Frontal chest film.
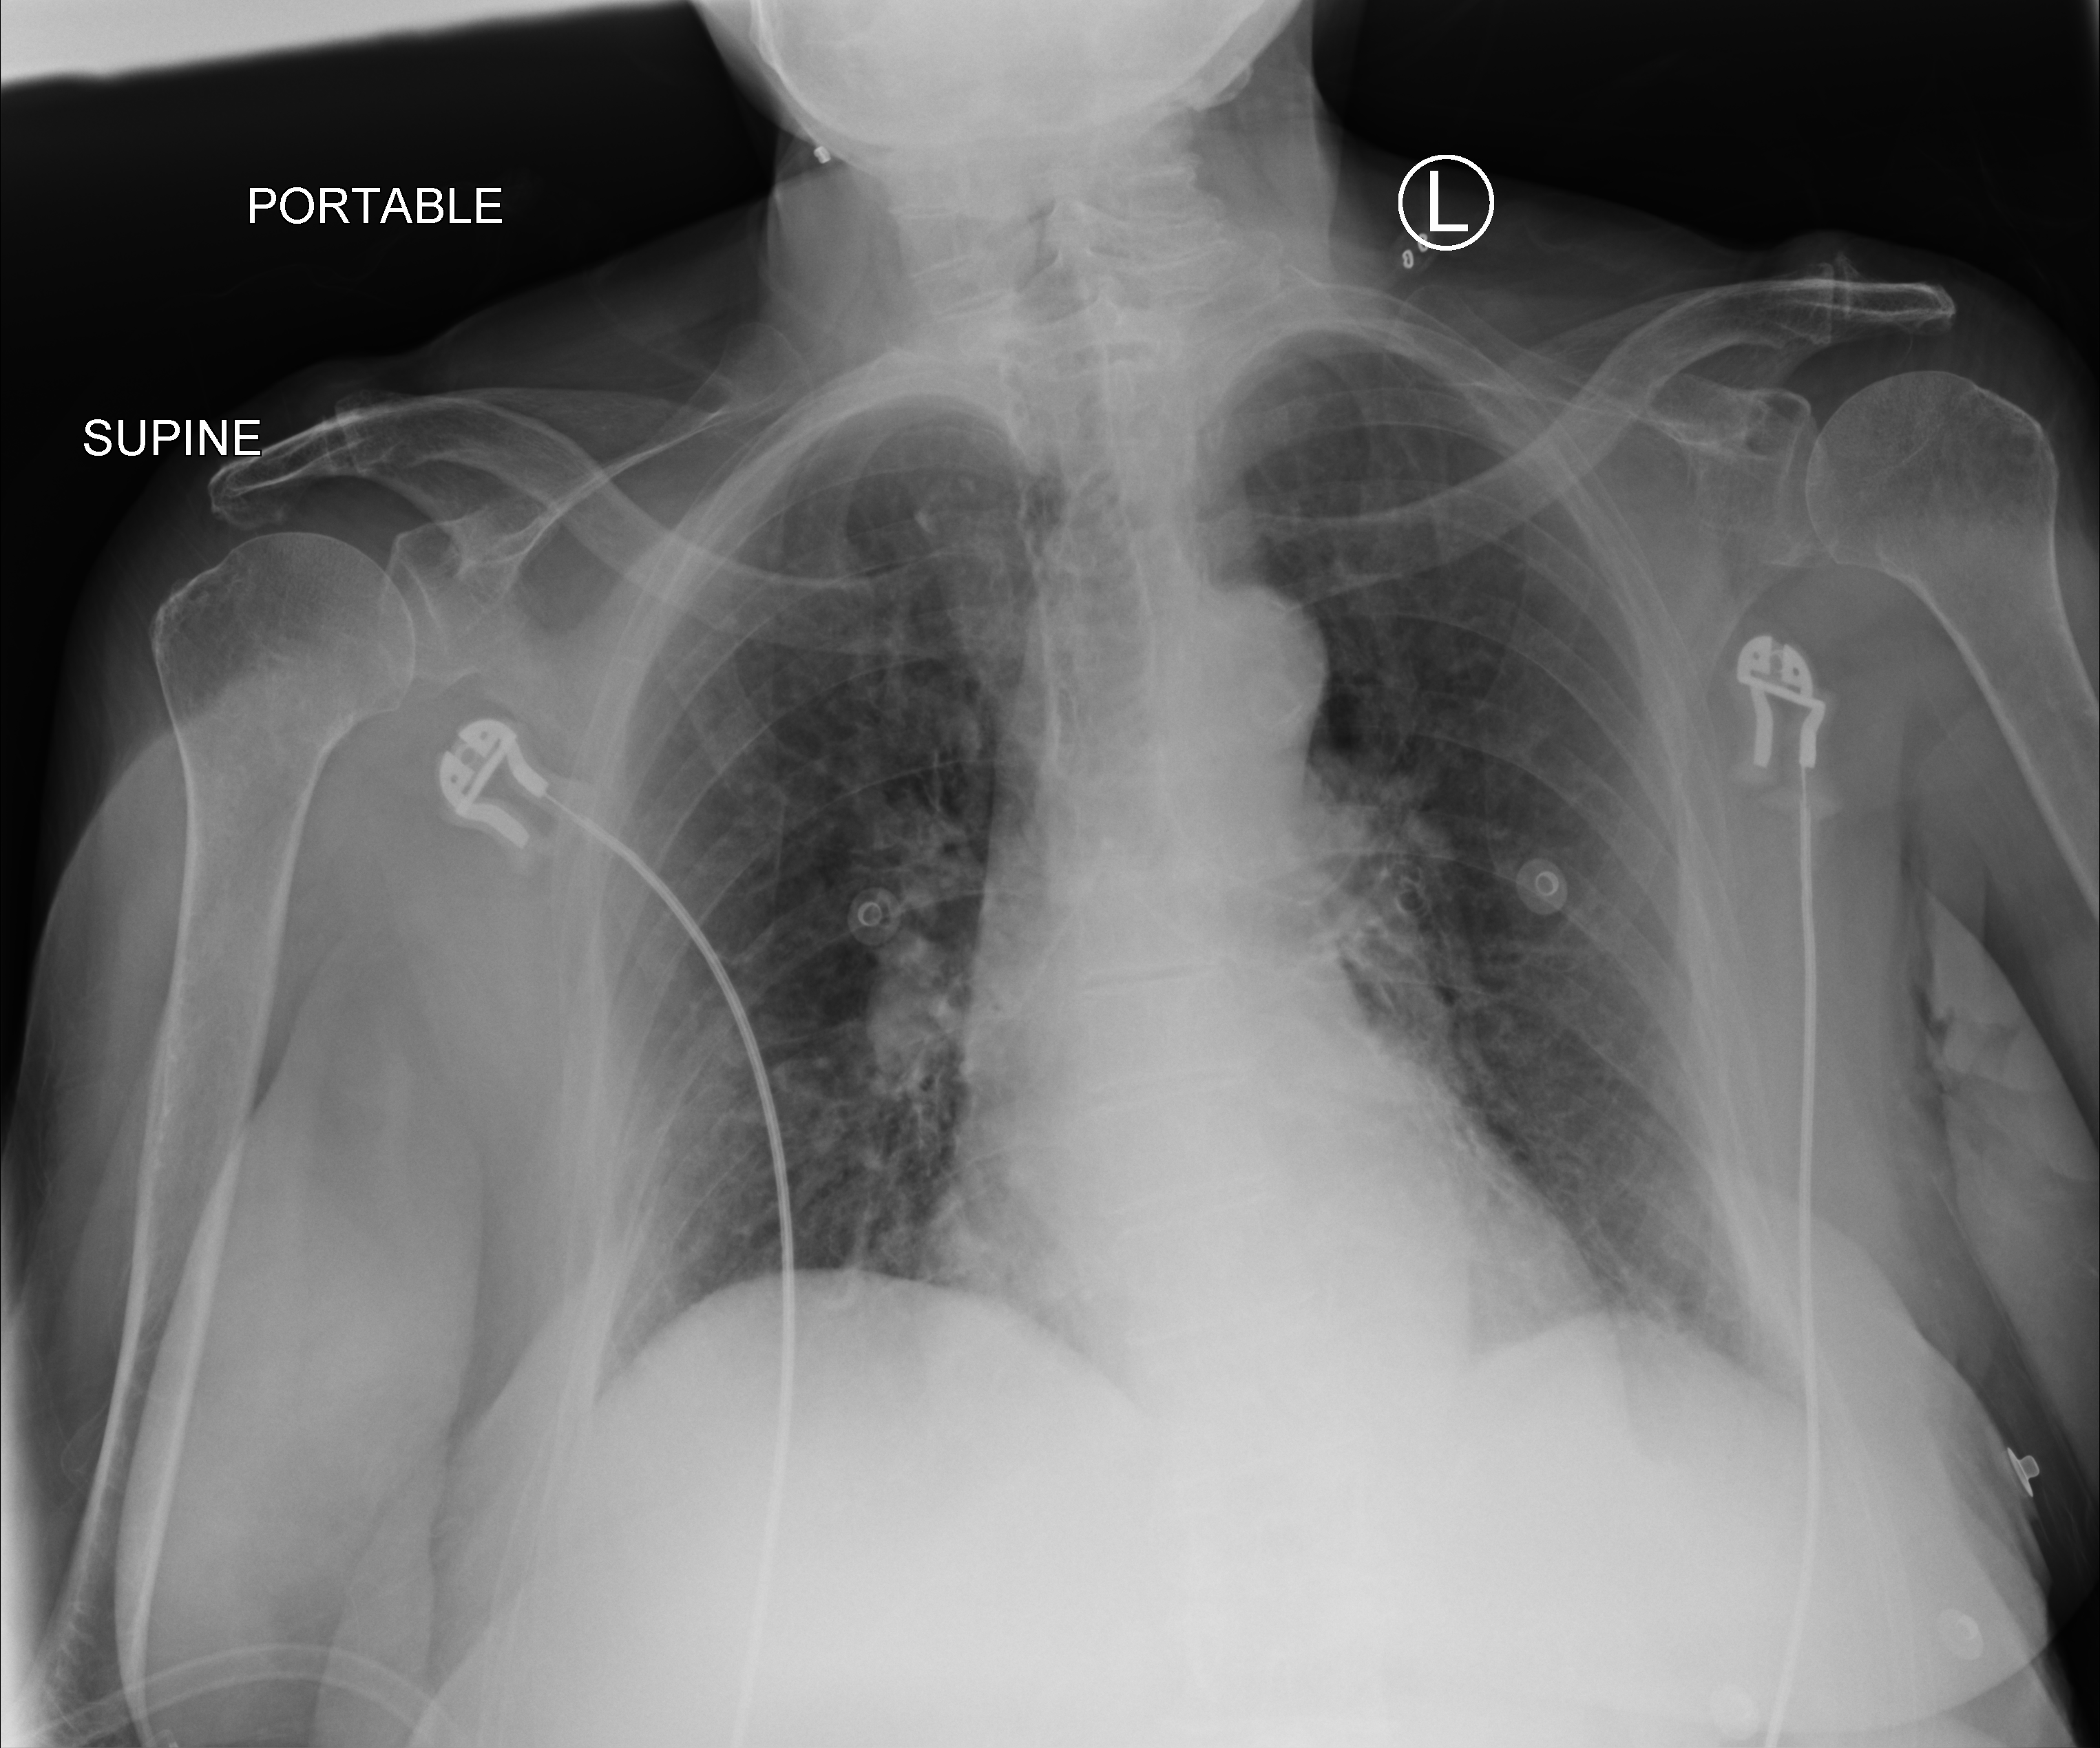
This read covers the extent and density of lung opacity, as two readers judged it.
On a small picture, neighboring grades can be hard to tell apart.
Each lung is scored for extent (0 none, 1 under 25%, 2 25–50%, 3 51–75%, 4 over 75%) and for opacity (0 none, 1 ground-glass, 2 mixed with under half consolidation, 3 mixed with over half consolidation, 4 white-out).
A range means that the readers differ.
Right lung extent 0, opacity 0; left lung extent 0, opacity 0. Mean totals: extent 0 of 8, opacity 0 of 8.